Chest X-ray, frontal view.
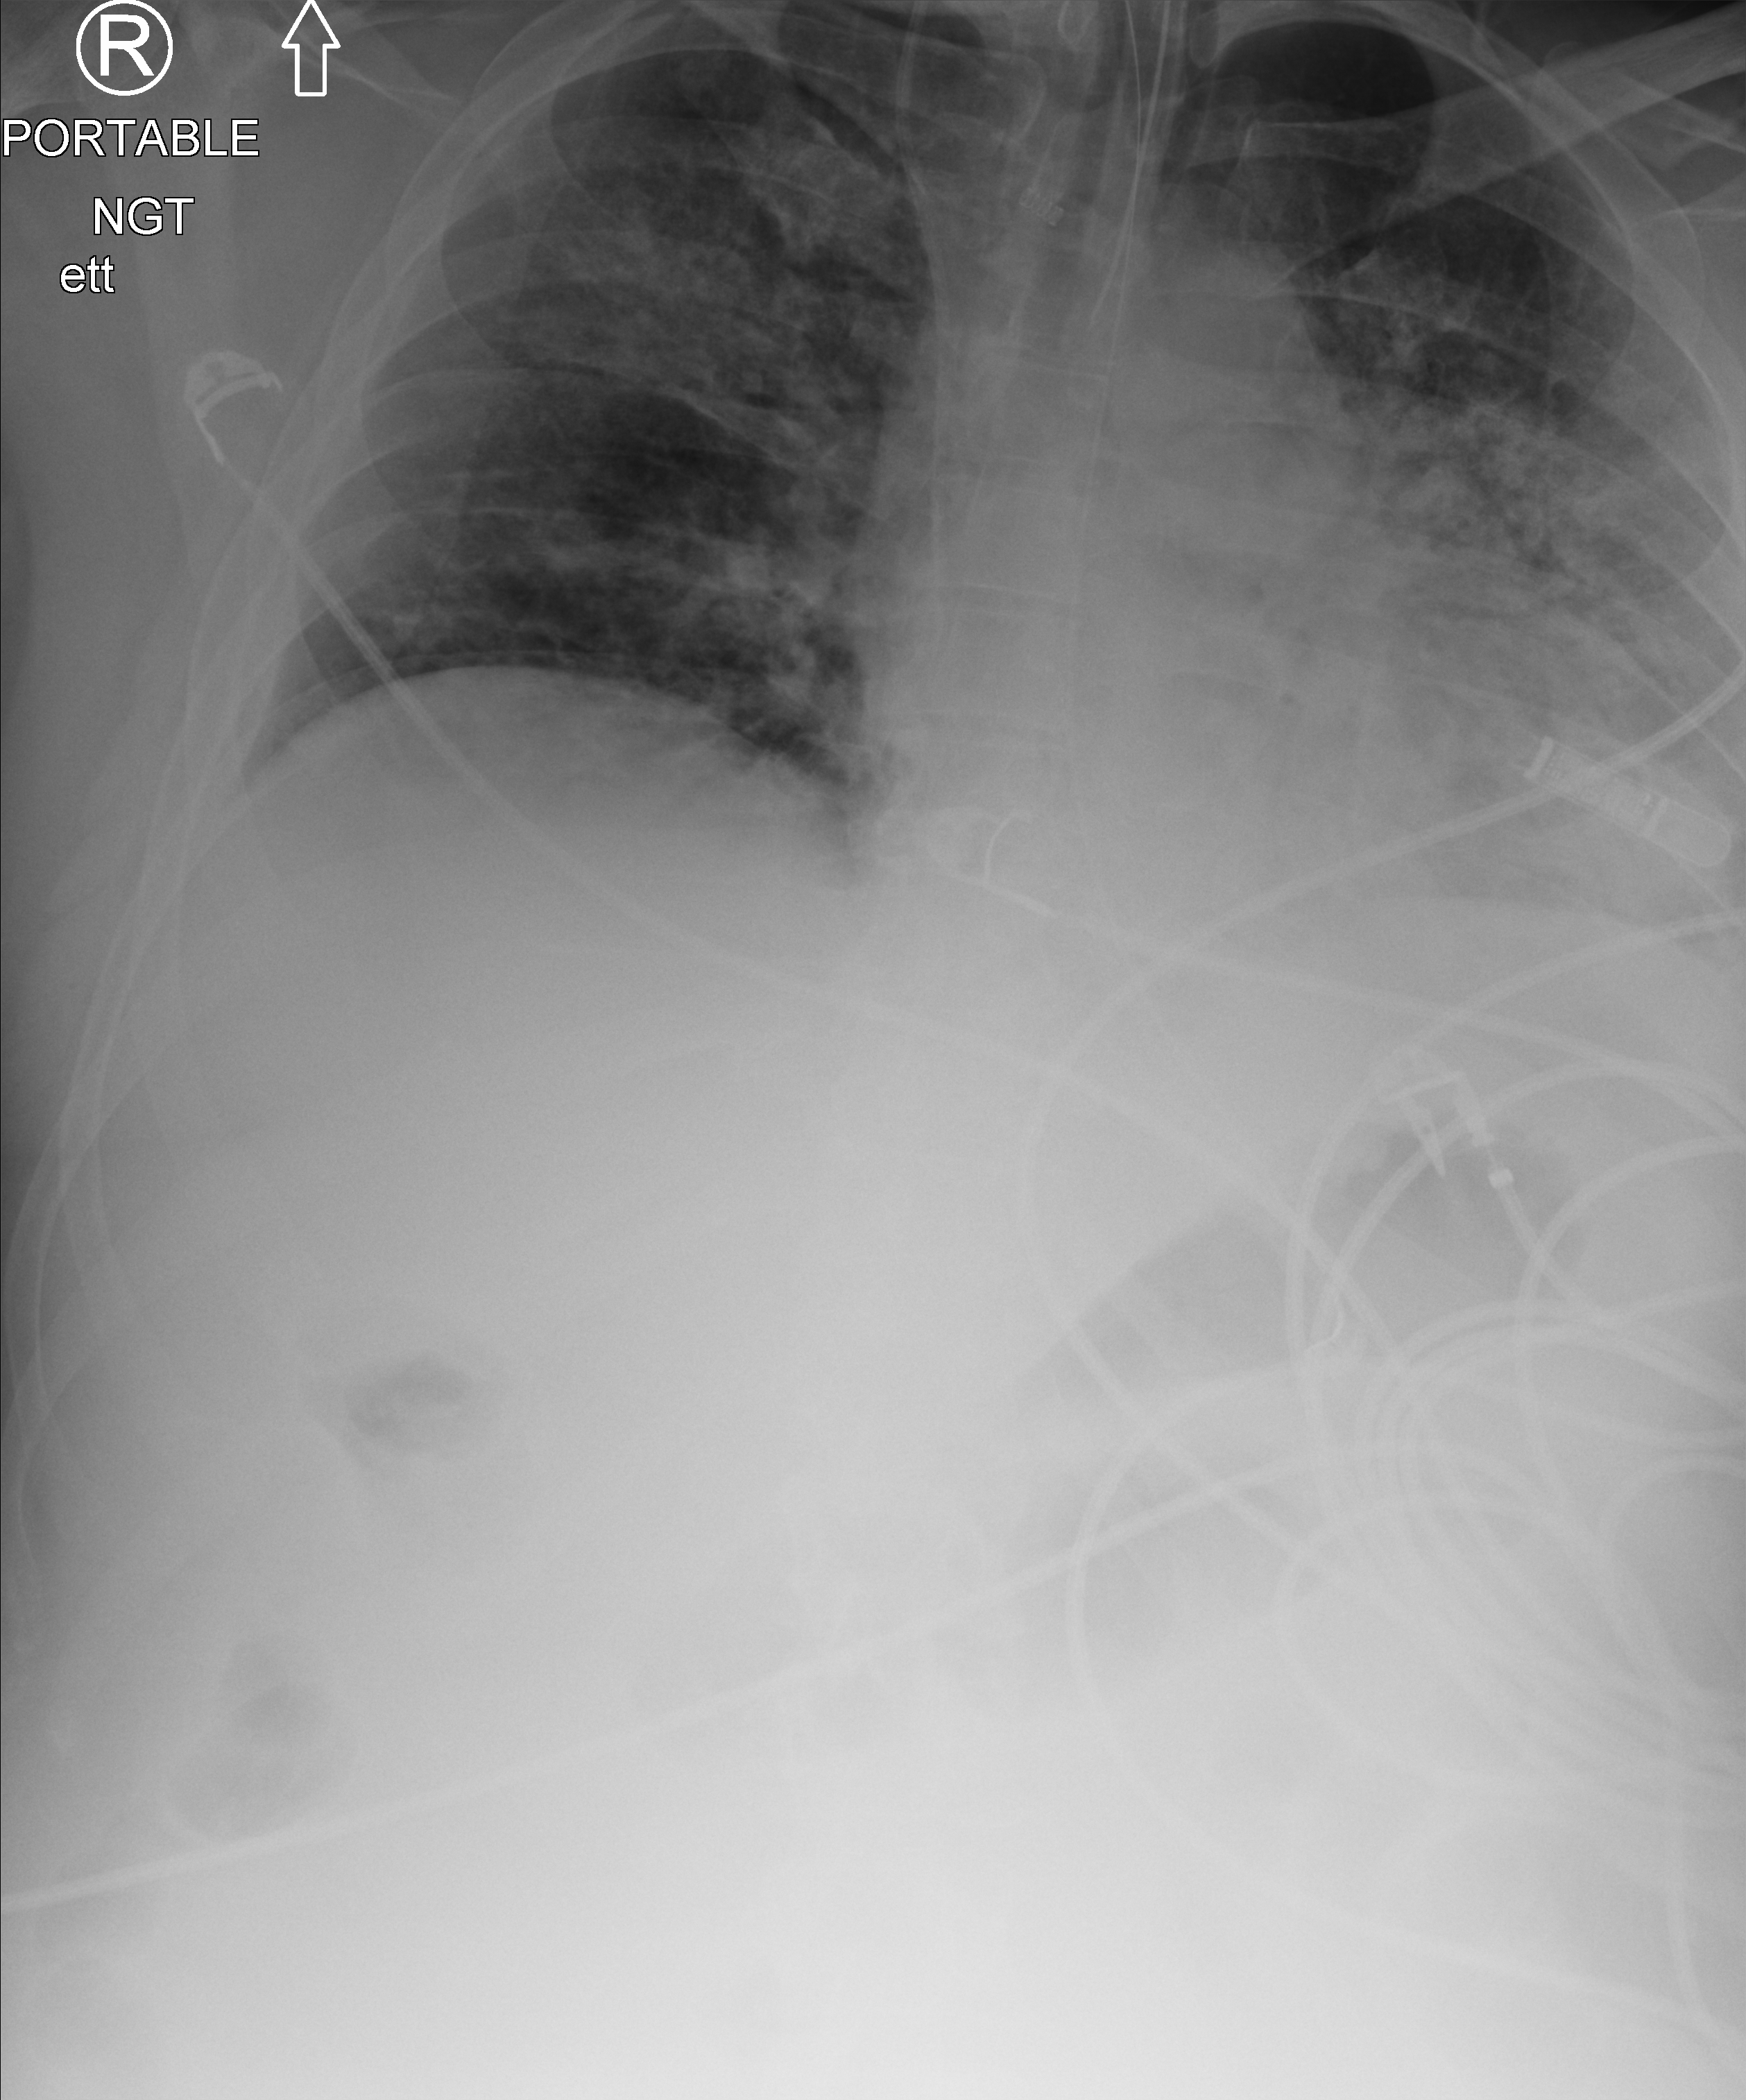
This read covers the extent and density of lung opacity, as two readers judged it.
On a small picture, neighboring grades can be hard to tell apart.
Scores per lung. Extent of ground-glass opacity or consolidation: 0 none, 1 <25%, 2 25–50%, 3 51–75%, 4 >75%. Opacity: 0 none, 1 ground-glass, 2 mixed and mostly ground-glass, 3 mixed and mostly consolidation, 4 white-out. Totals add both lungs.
Reader 1: extent right 4, left 4 (total 8); opacity right 2, left 3 (total 5).
Reader 2: extent right 4, left 4 (total 8); opacity right 2, left 3 (total 5).